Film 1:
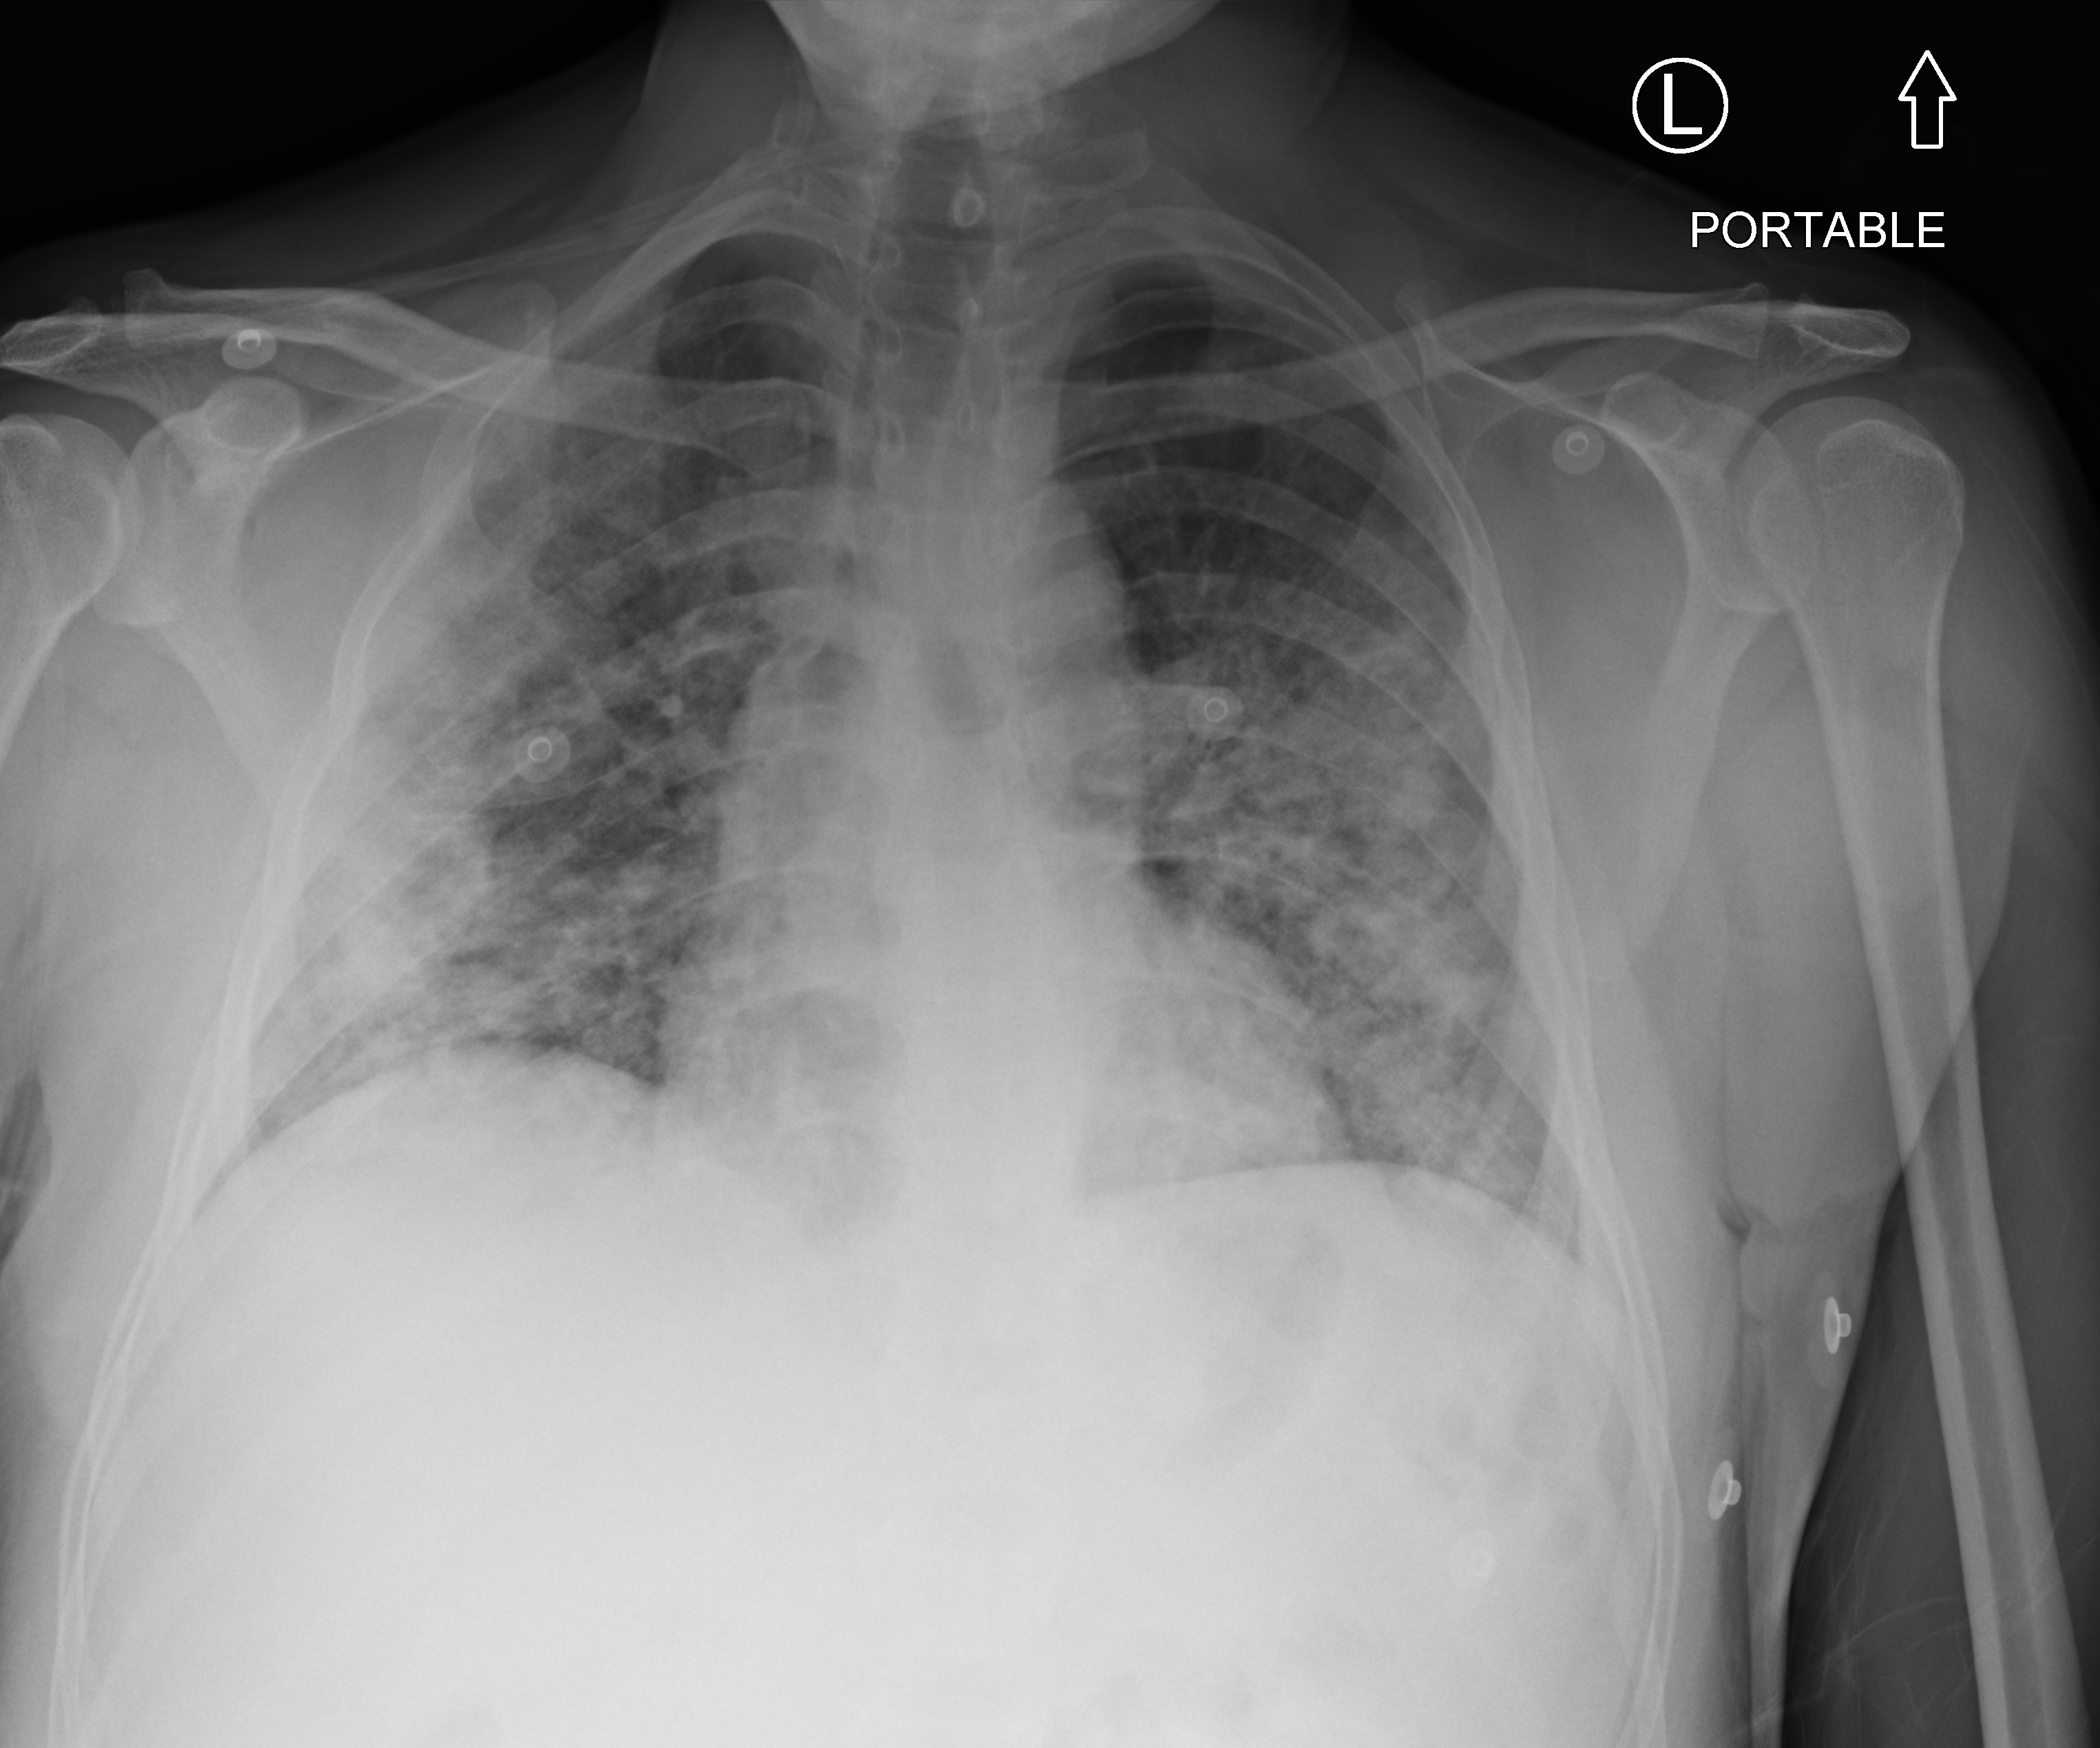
Frontal chest film.
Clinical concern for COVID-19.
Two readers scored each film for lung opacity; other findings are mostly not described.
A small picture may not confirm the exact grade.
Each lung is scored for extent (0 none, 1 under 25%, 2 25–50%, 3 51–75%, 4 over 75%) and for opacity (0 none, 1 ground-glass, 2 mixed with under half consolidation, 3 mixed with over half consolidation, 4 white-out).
Reader 1: extent right 4, left 3 (total 7); opacity right 3, left 3 (total 6).
Reader 2: extent right 3, left 3 (total 6); opacity right 3, left 3 (total 6).
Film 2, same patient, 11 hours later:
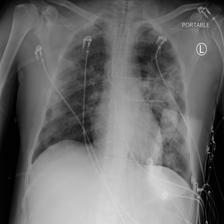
Reader 1: extent right 3, left 3 (total 6); opacity right 3, left 3 (total 6).
Reader 2: extent right 3, left 3 (total 6); opacity right 3, left 3 (total 6).
Mean total extent fell from 6.5 of 8 on the first film to 6 on the last.